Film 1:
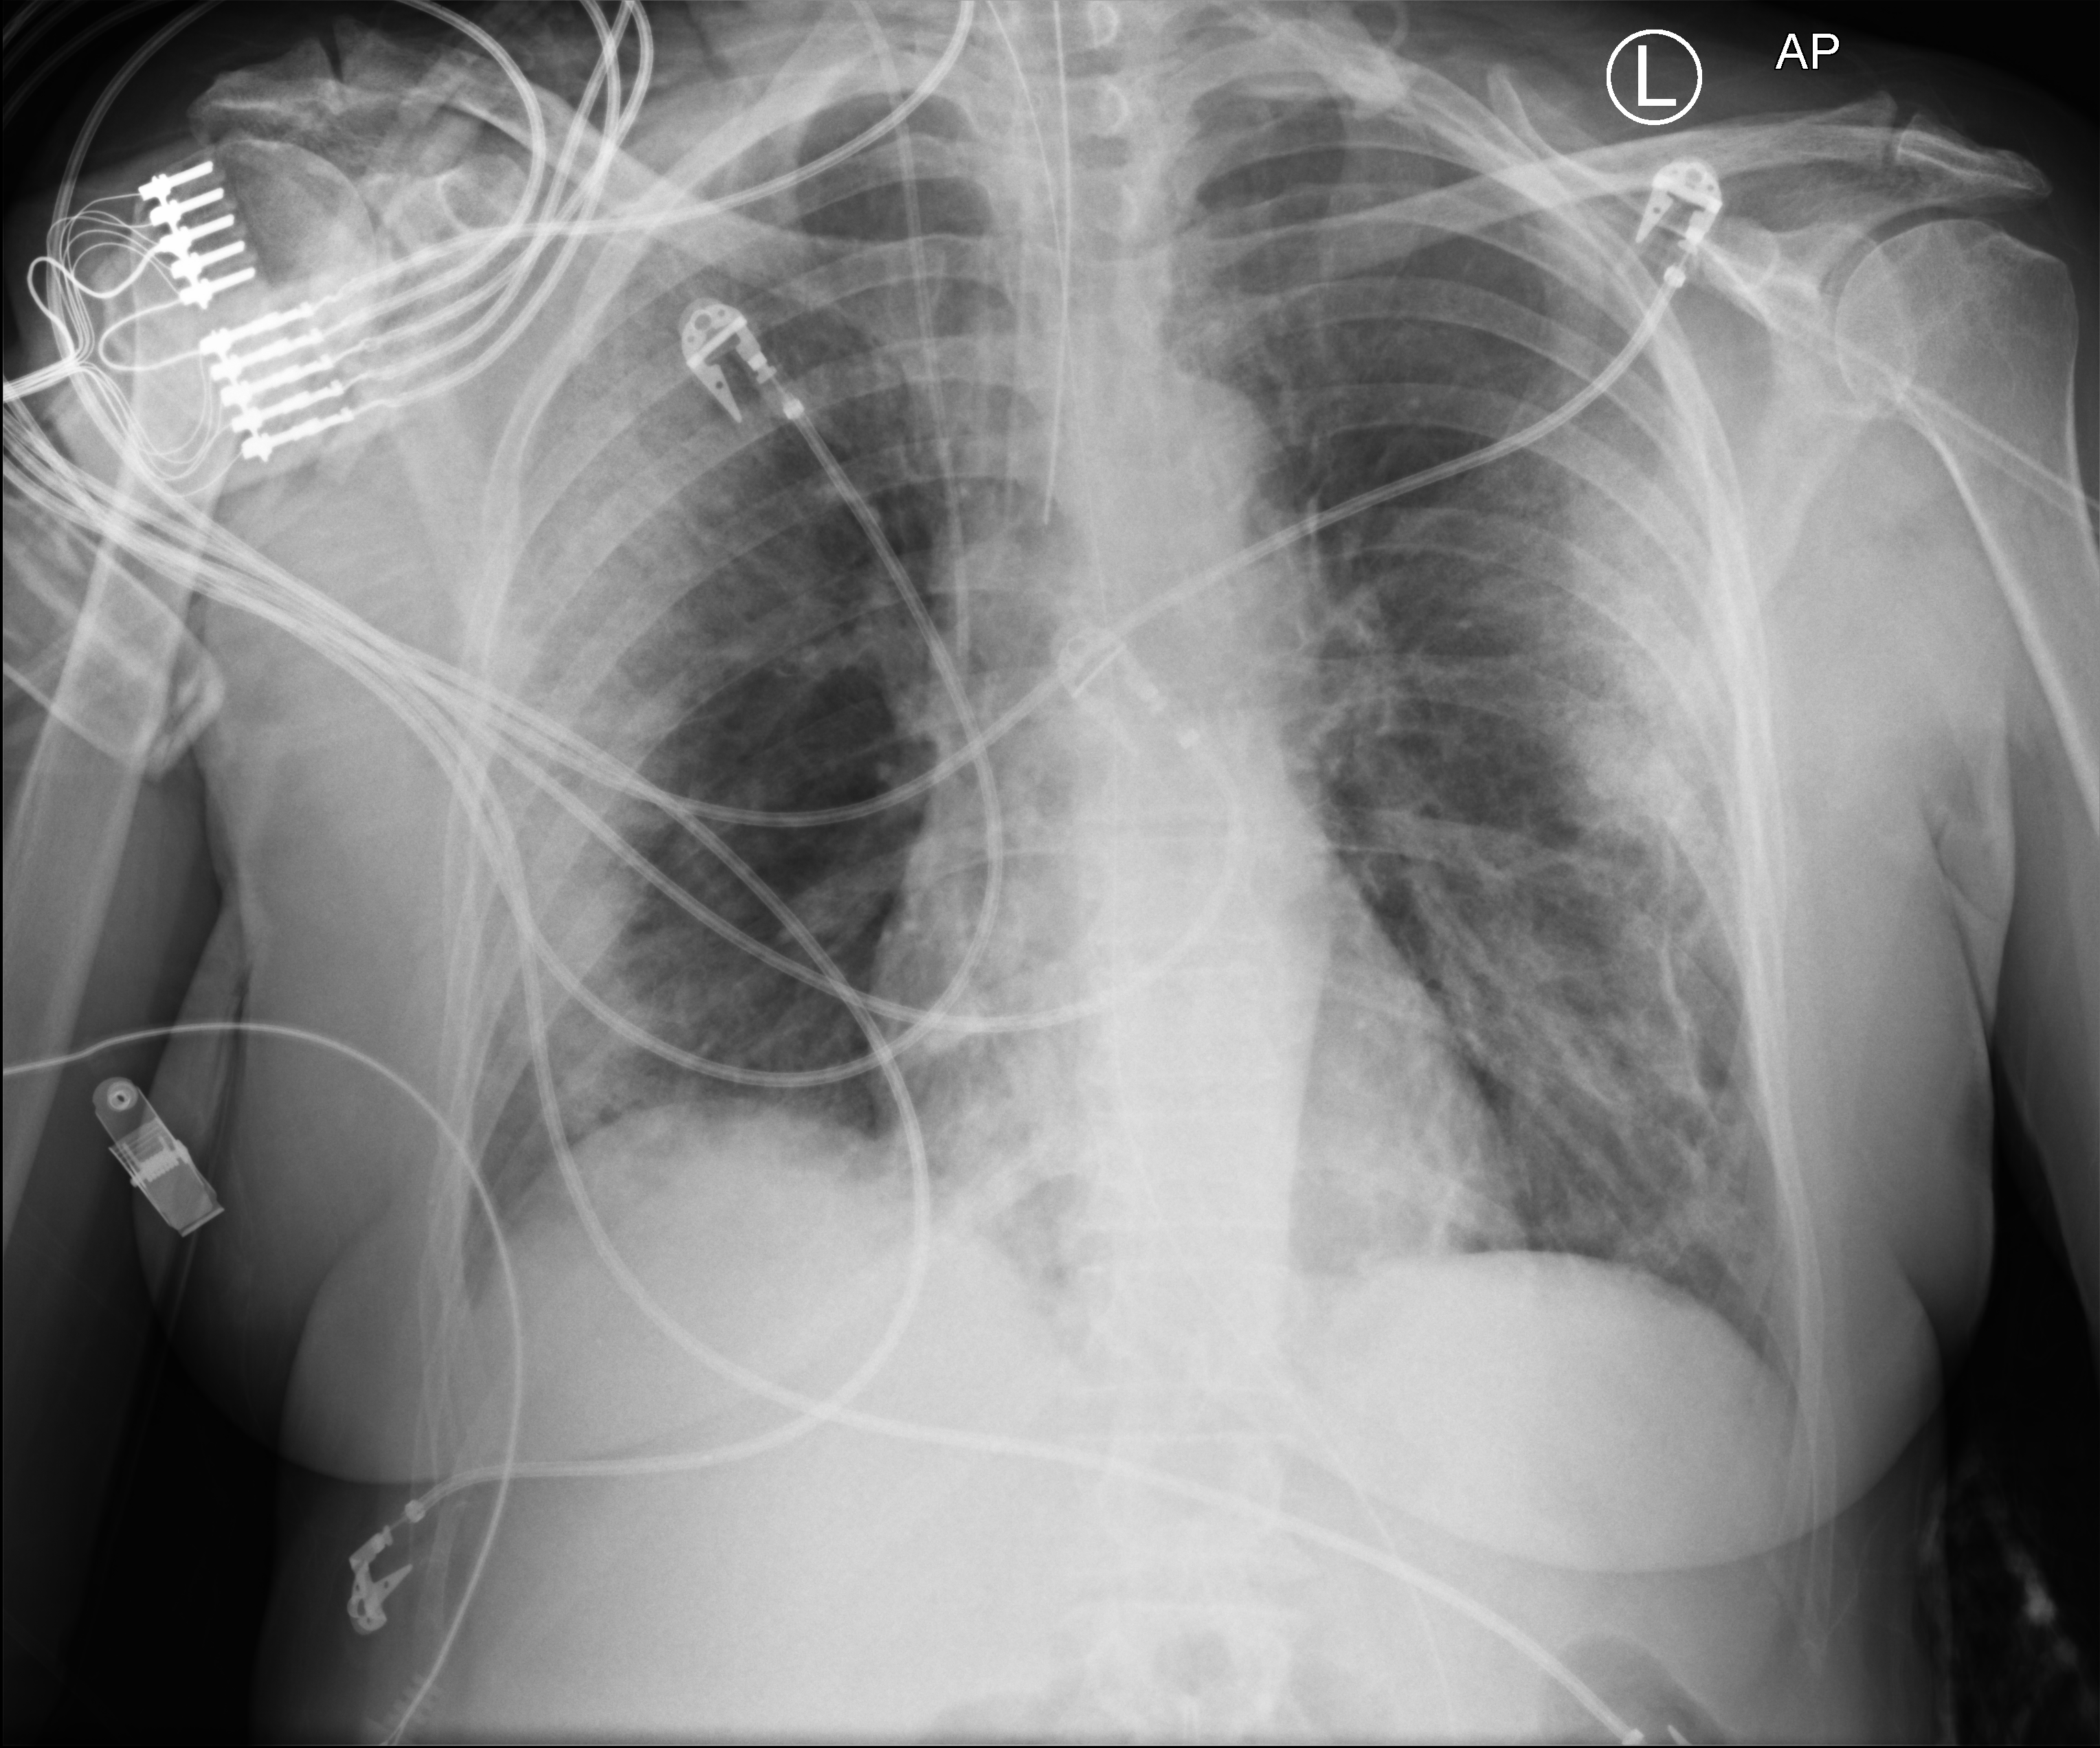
Chest X-ray, frontal view.
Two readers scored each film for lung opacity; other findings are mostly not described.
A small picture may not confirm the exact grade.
Right lung: one reader saw mixed opacity, mostly ground-glass, involving 51–75%; the other saw mixed opacity, mostly consolidation, involving 51–75%. Left lung: one reader saw ground-glass opacity, involving 25–50%; the other saw mixed opacity, mostly ground-glass, involving 51–75%.
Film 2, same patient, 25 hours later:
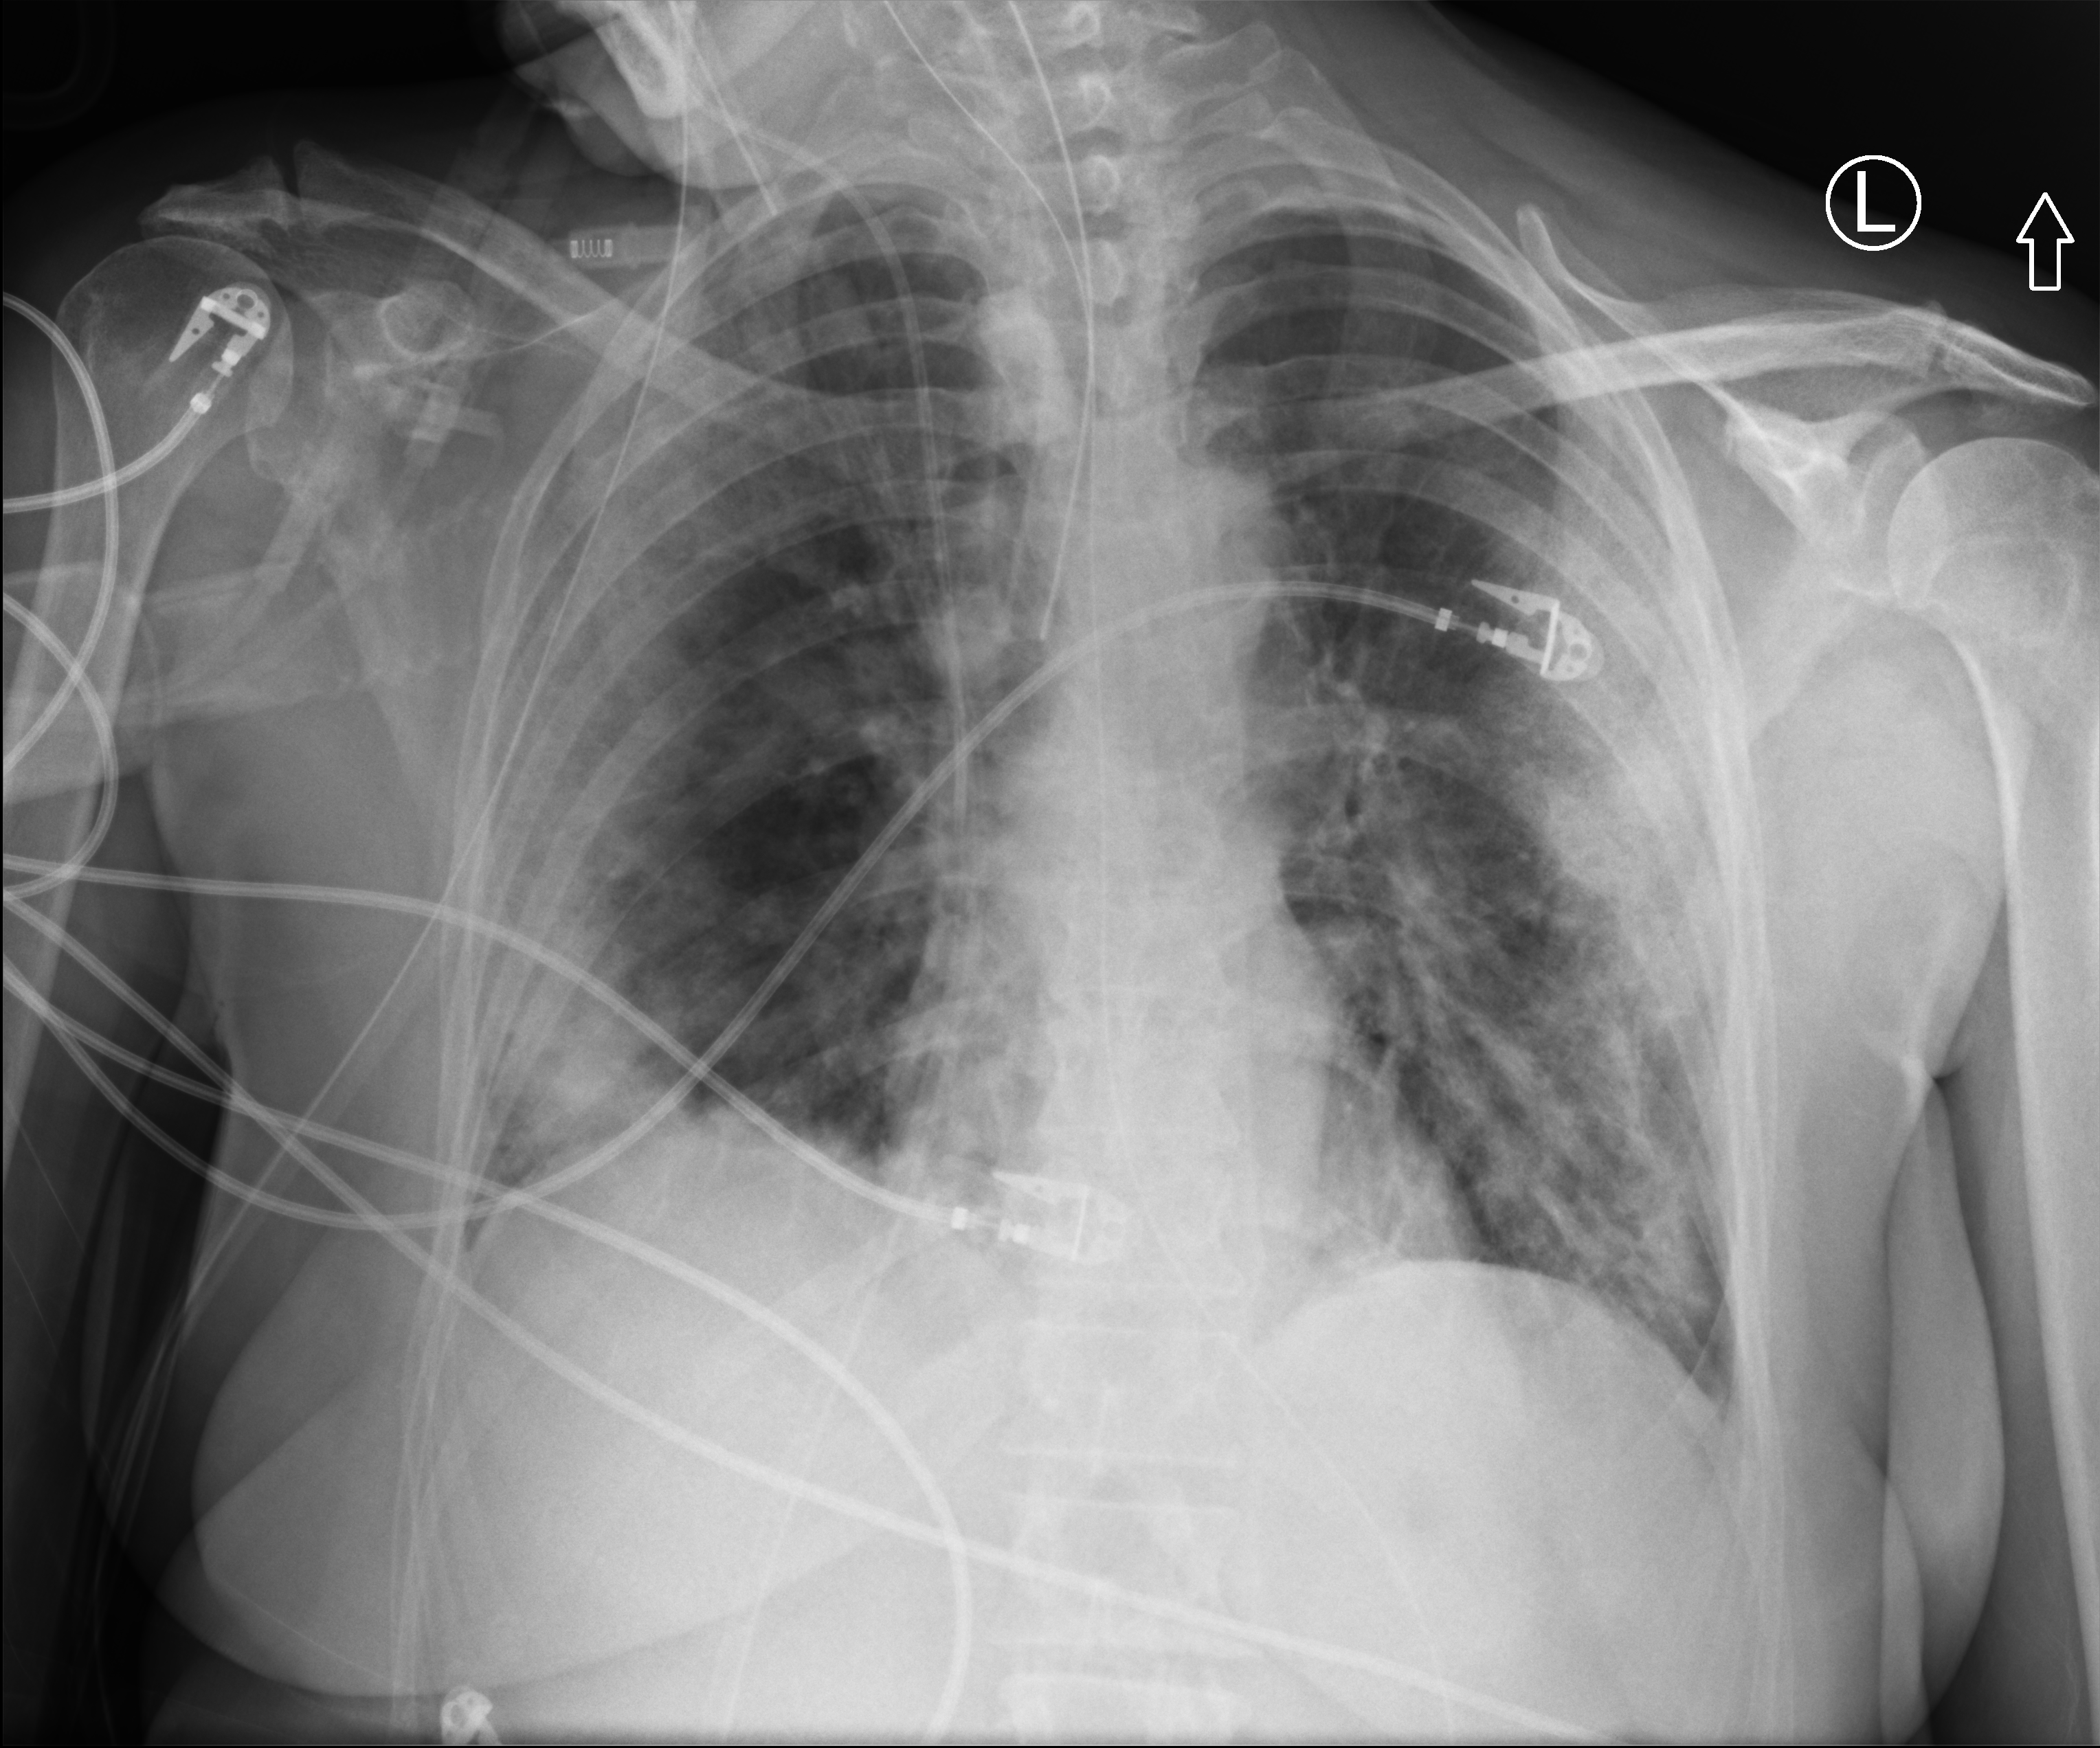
Right lung: mixed opacity, mostly ground-glass, involving 51–100% (readers differ). Left lung: mixed opacity, mostly ground-glass, involving 25–75% (readers differ).
From the first film to the last, mean total extent rose from 5.5 to 6 of 8.